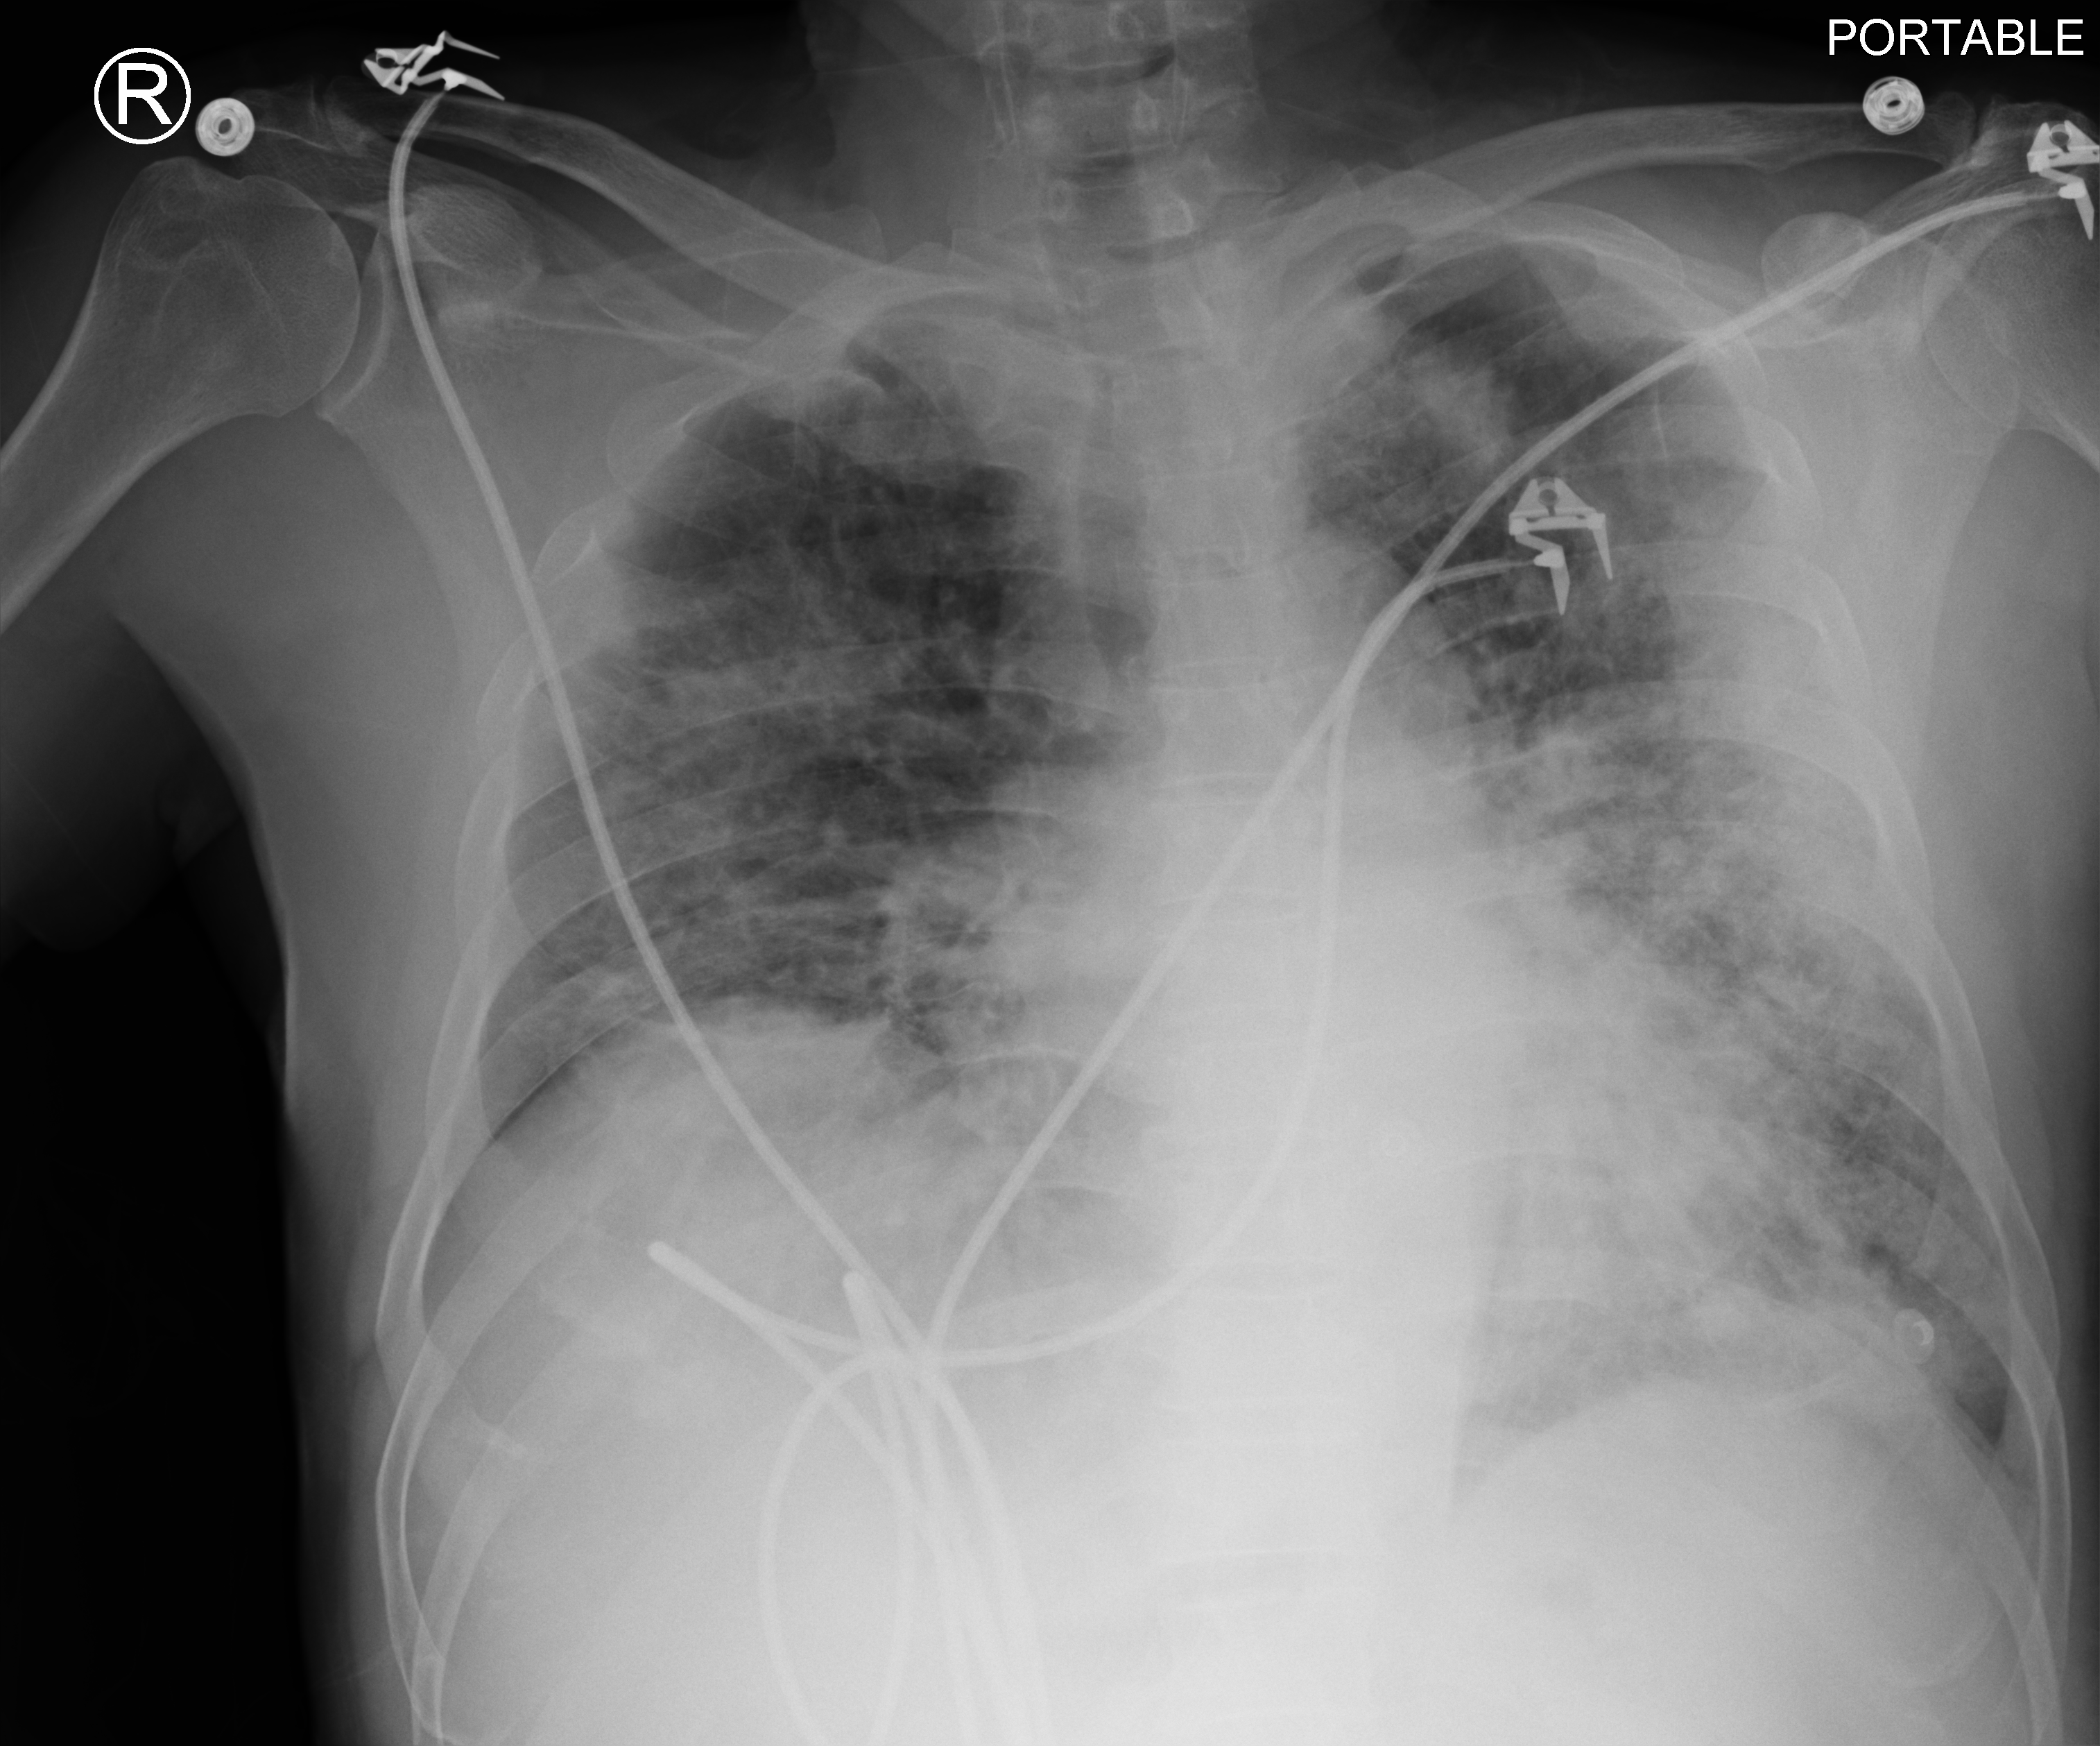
Frontal chest film.
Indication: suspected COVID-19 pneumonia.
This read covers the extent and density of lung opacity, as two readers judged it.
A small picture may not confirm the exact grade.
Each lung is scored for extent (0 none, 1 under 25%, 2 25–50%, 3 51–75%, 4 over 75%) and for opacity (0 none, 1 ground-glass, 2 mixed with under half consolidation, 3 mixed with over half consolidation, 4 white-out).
{"reads": [{"right_extent": 4, "right_opacity": 2, "left_extent": 4, "left_opacity": 3}, {"right_extent": 3, "right_opacity": 1, "left_extent": 4, "left_opacity": 3}]}